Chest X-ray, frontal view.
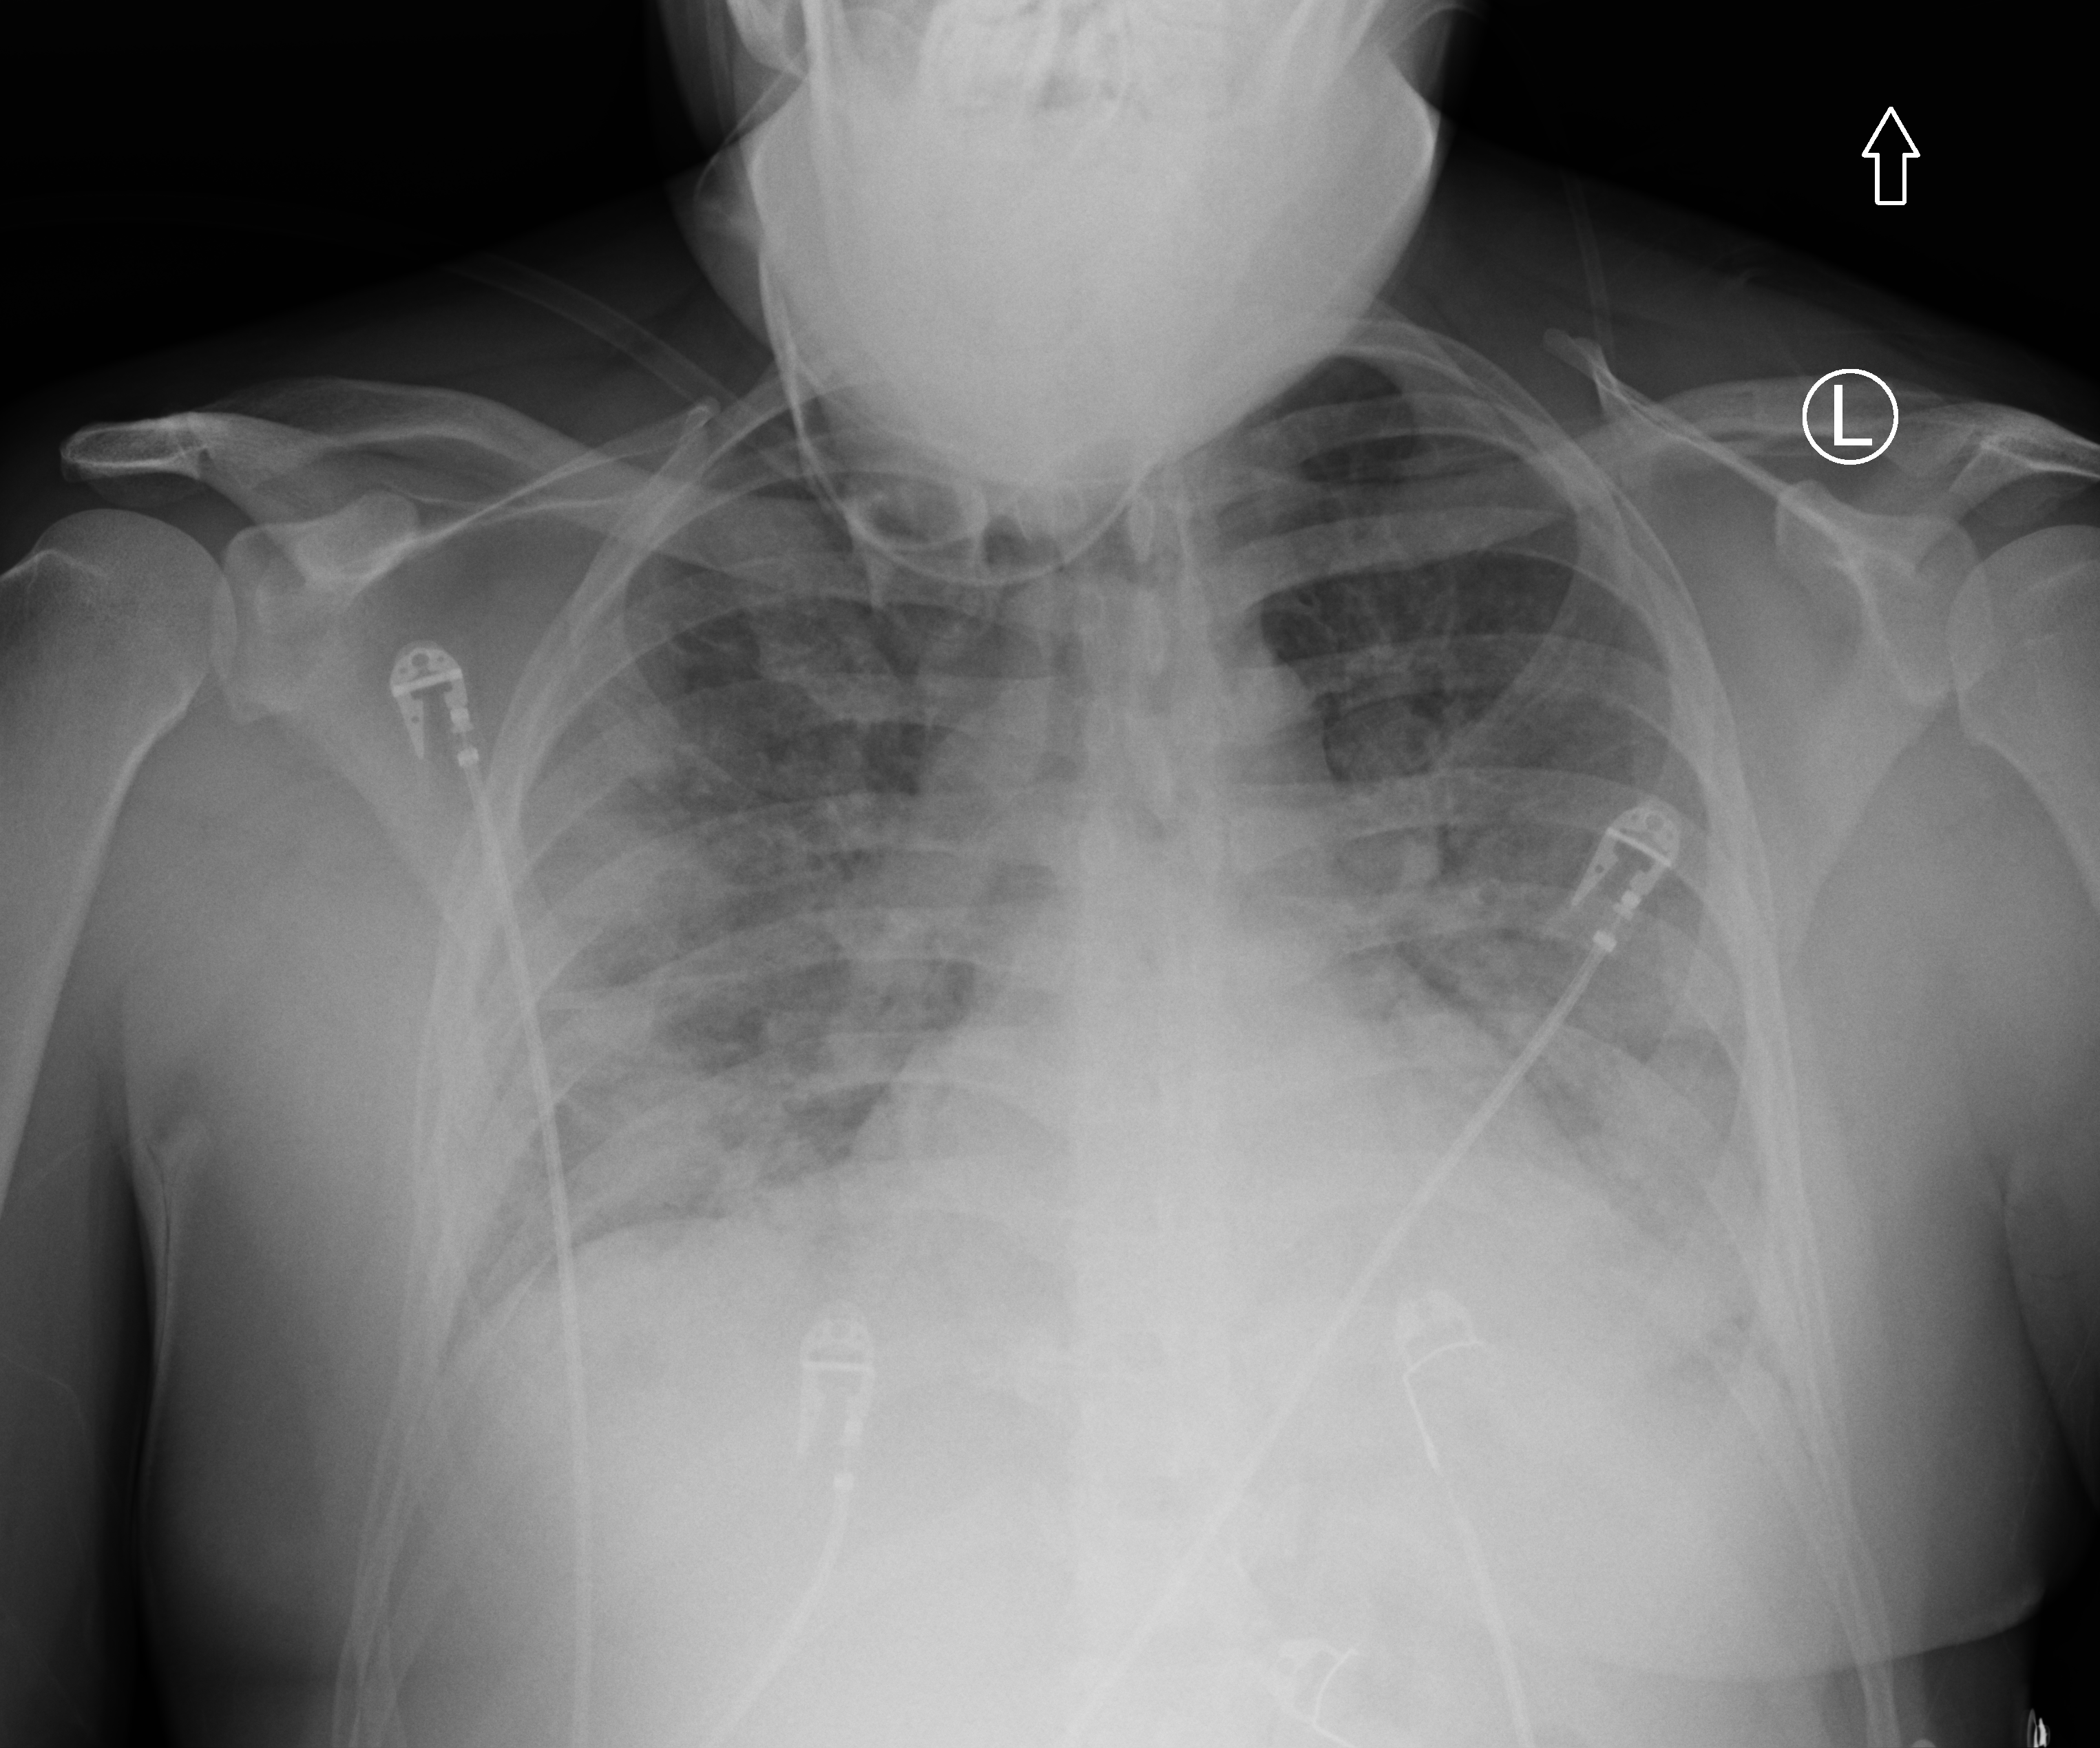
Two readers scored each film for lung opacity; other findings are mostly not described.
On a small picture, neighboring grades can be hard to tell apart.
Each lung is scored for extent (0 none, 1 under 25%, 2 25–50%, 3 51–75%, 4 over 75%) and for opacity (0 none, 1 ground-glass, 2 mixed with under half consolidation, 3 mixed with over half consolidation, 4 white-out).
Reader 1: extent right 4, left 3 (total 7); opacity right 3, left 3 (total 6).
Reader 2: extent right 3, left 3 (total 6); opacity right 3, left 3 (total 6).